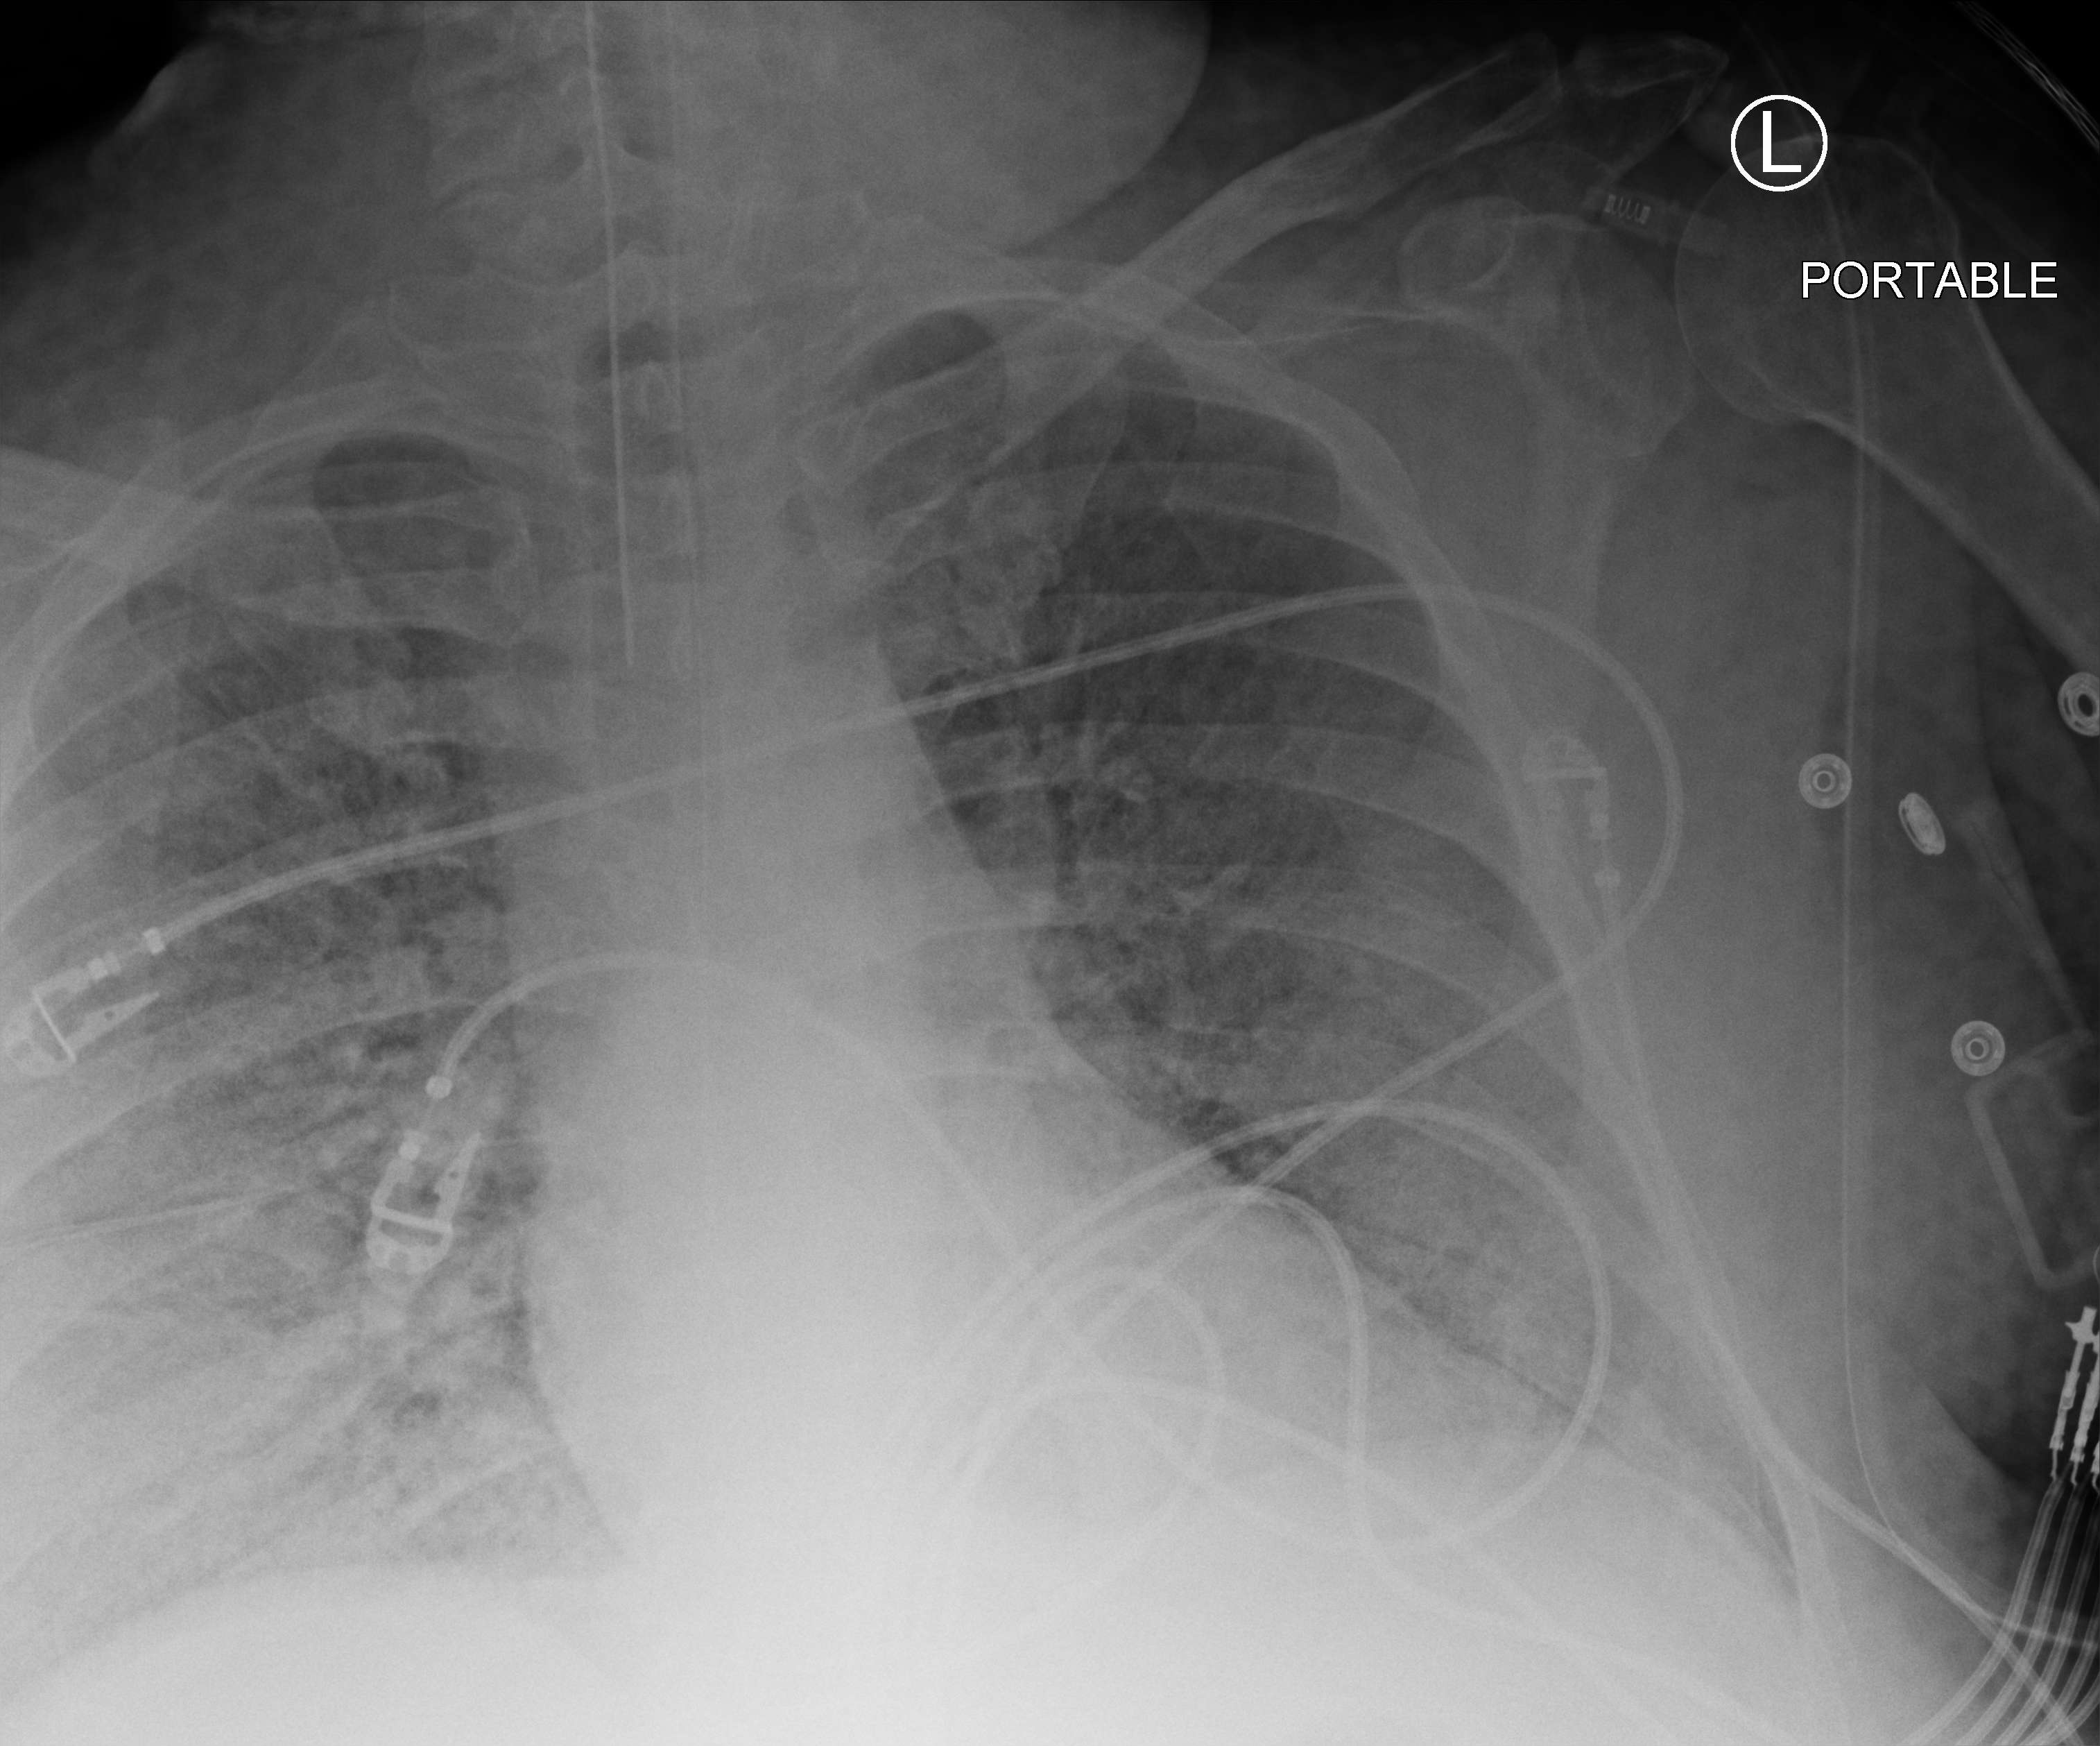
Frontal chest film.
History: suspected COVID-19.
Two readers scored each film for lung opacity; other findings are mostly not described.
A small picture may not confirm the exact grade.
Right lung: the densest grade of opacity (grade 4, white-out), involving over 75%. Left lung: mixed opacity, mostly consolidation, involving over 75%.